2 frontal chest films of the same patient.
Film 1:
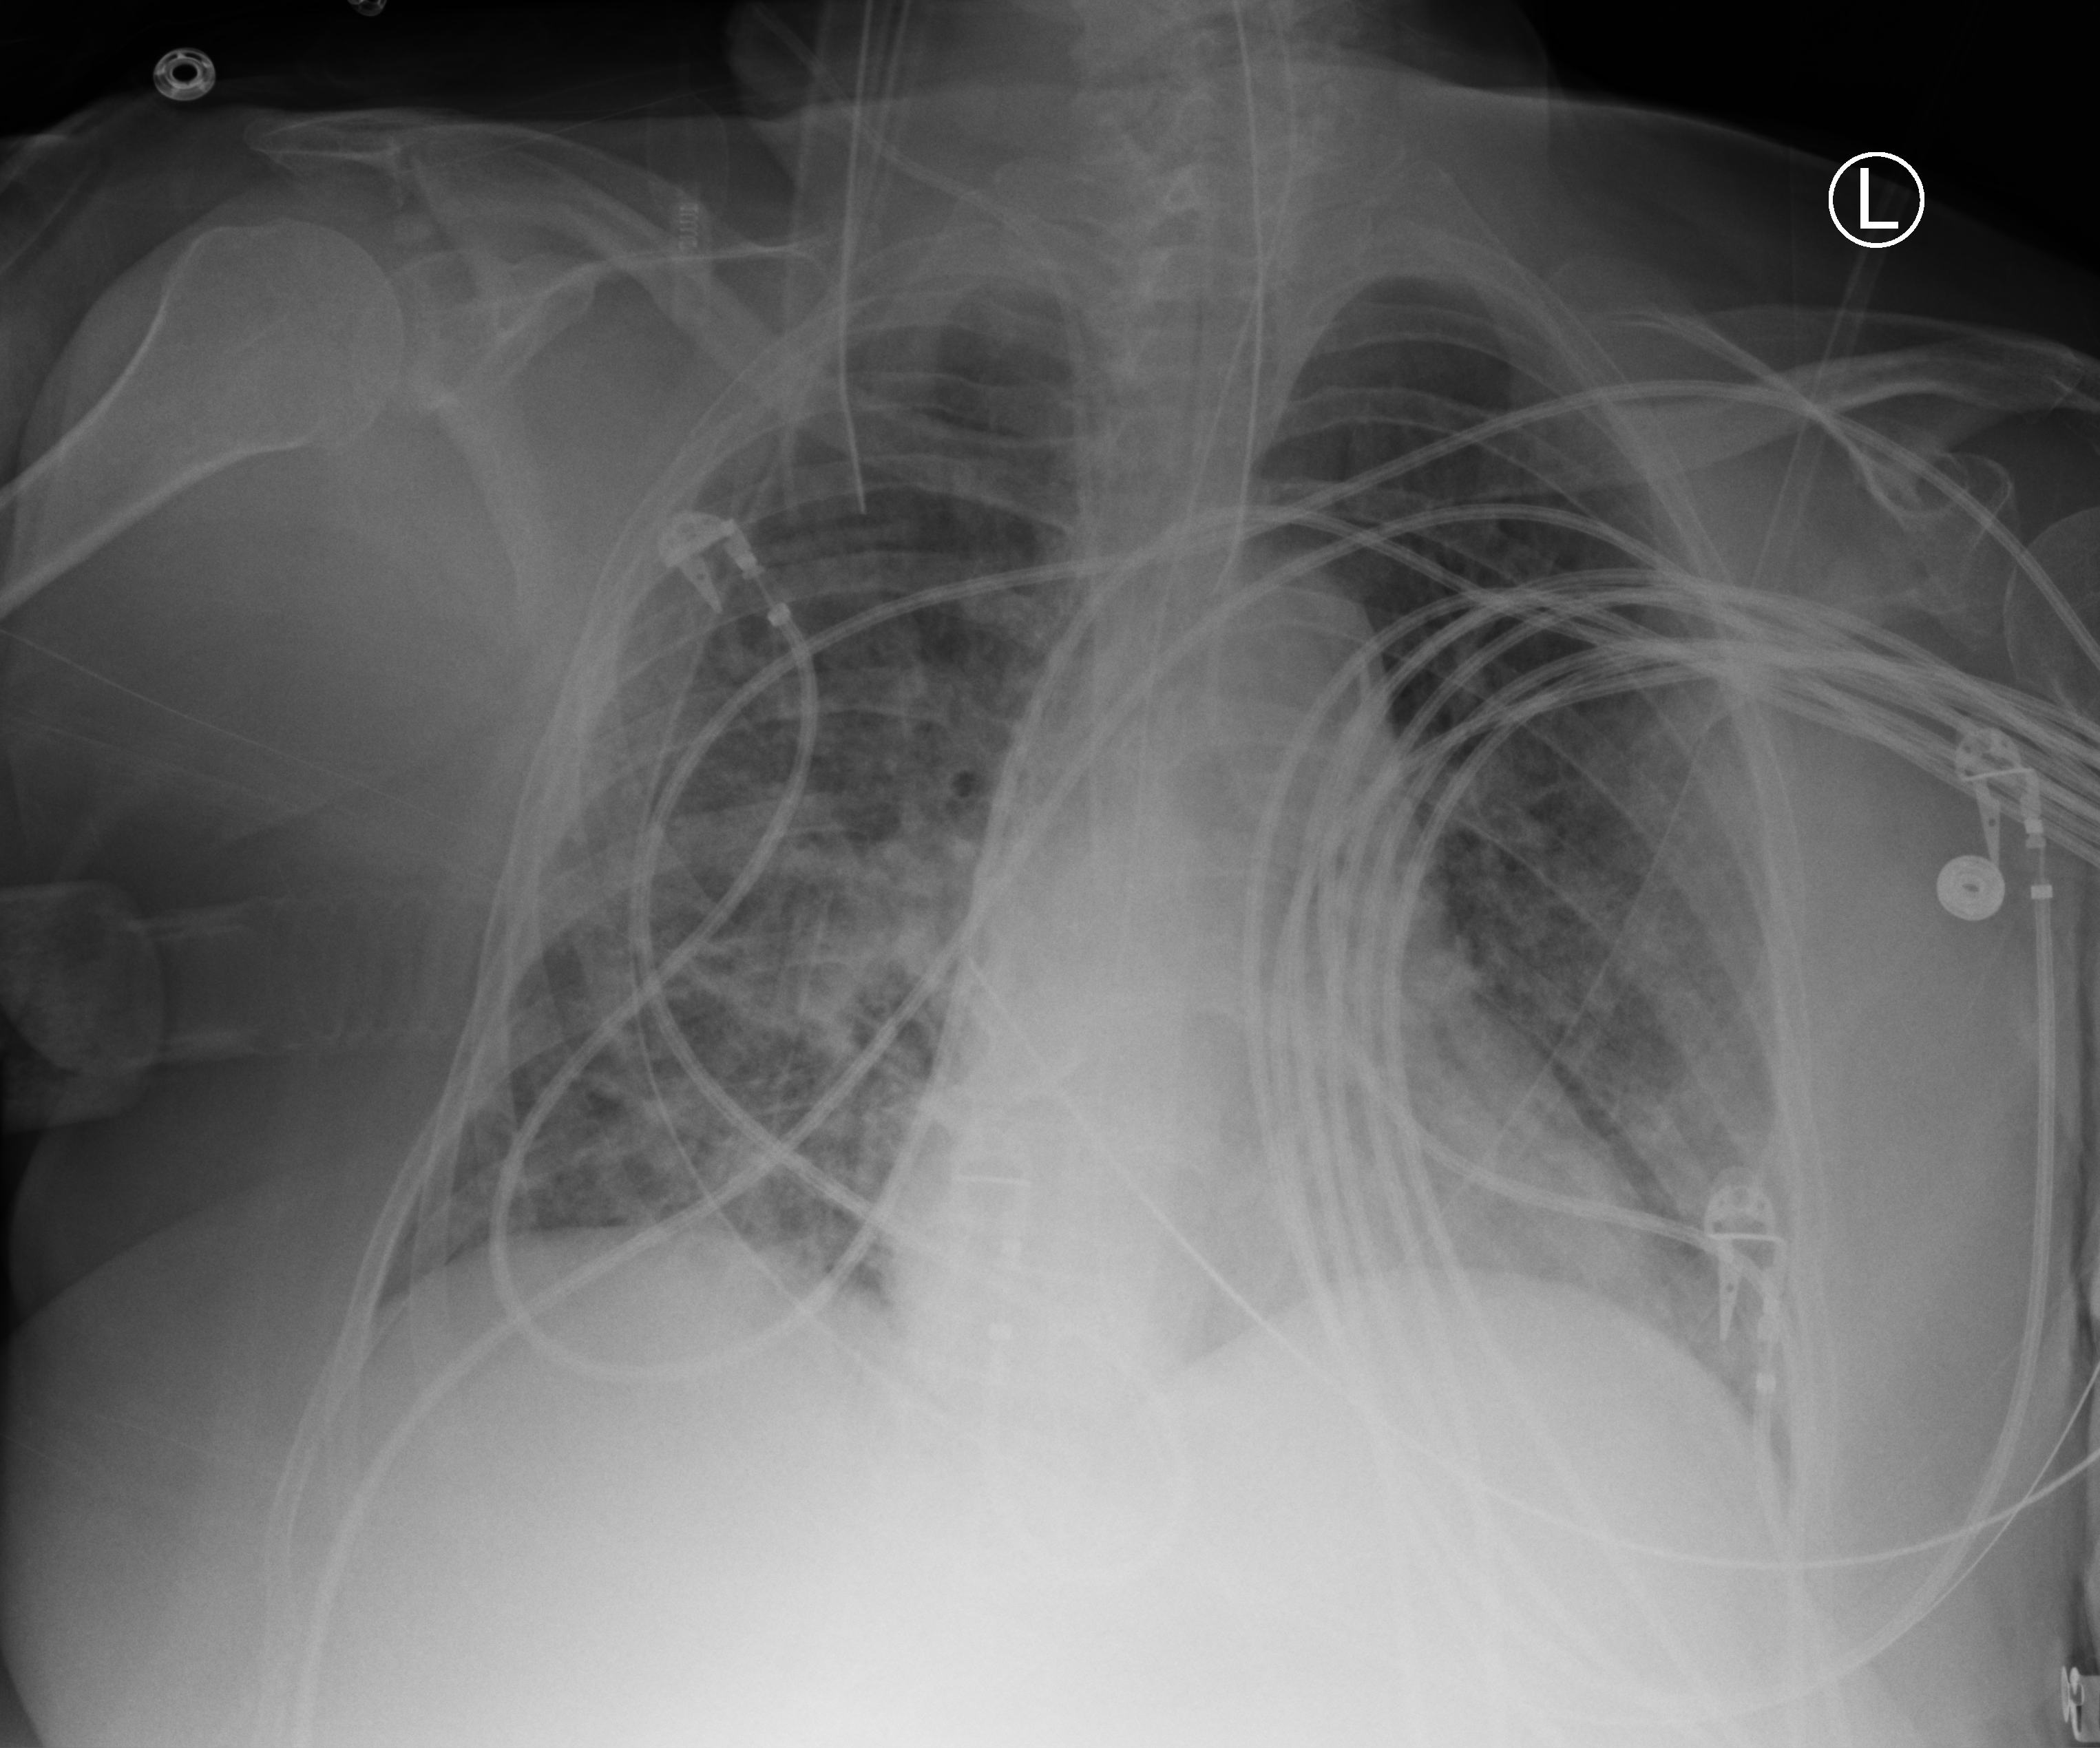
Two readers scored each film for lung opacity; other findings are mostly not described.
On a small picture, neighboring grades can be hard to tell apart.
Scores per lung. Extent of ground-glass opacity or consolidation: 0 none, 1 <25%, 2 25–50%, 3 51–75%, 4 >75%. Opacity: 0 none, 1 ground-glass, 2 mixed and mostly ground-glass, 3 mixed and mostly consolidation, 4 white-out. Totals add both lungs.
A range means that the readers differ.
Right lung extent 3, opacity 1–2; left lung extent 2–3, opacity 1–2. Mean totals: extent 5.5 of 8, opacity 3 of 8.
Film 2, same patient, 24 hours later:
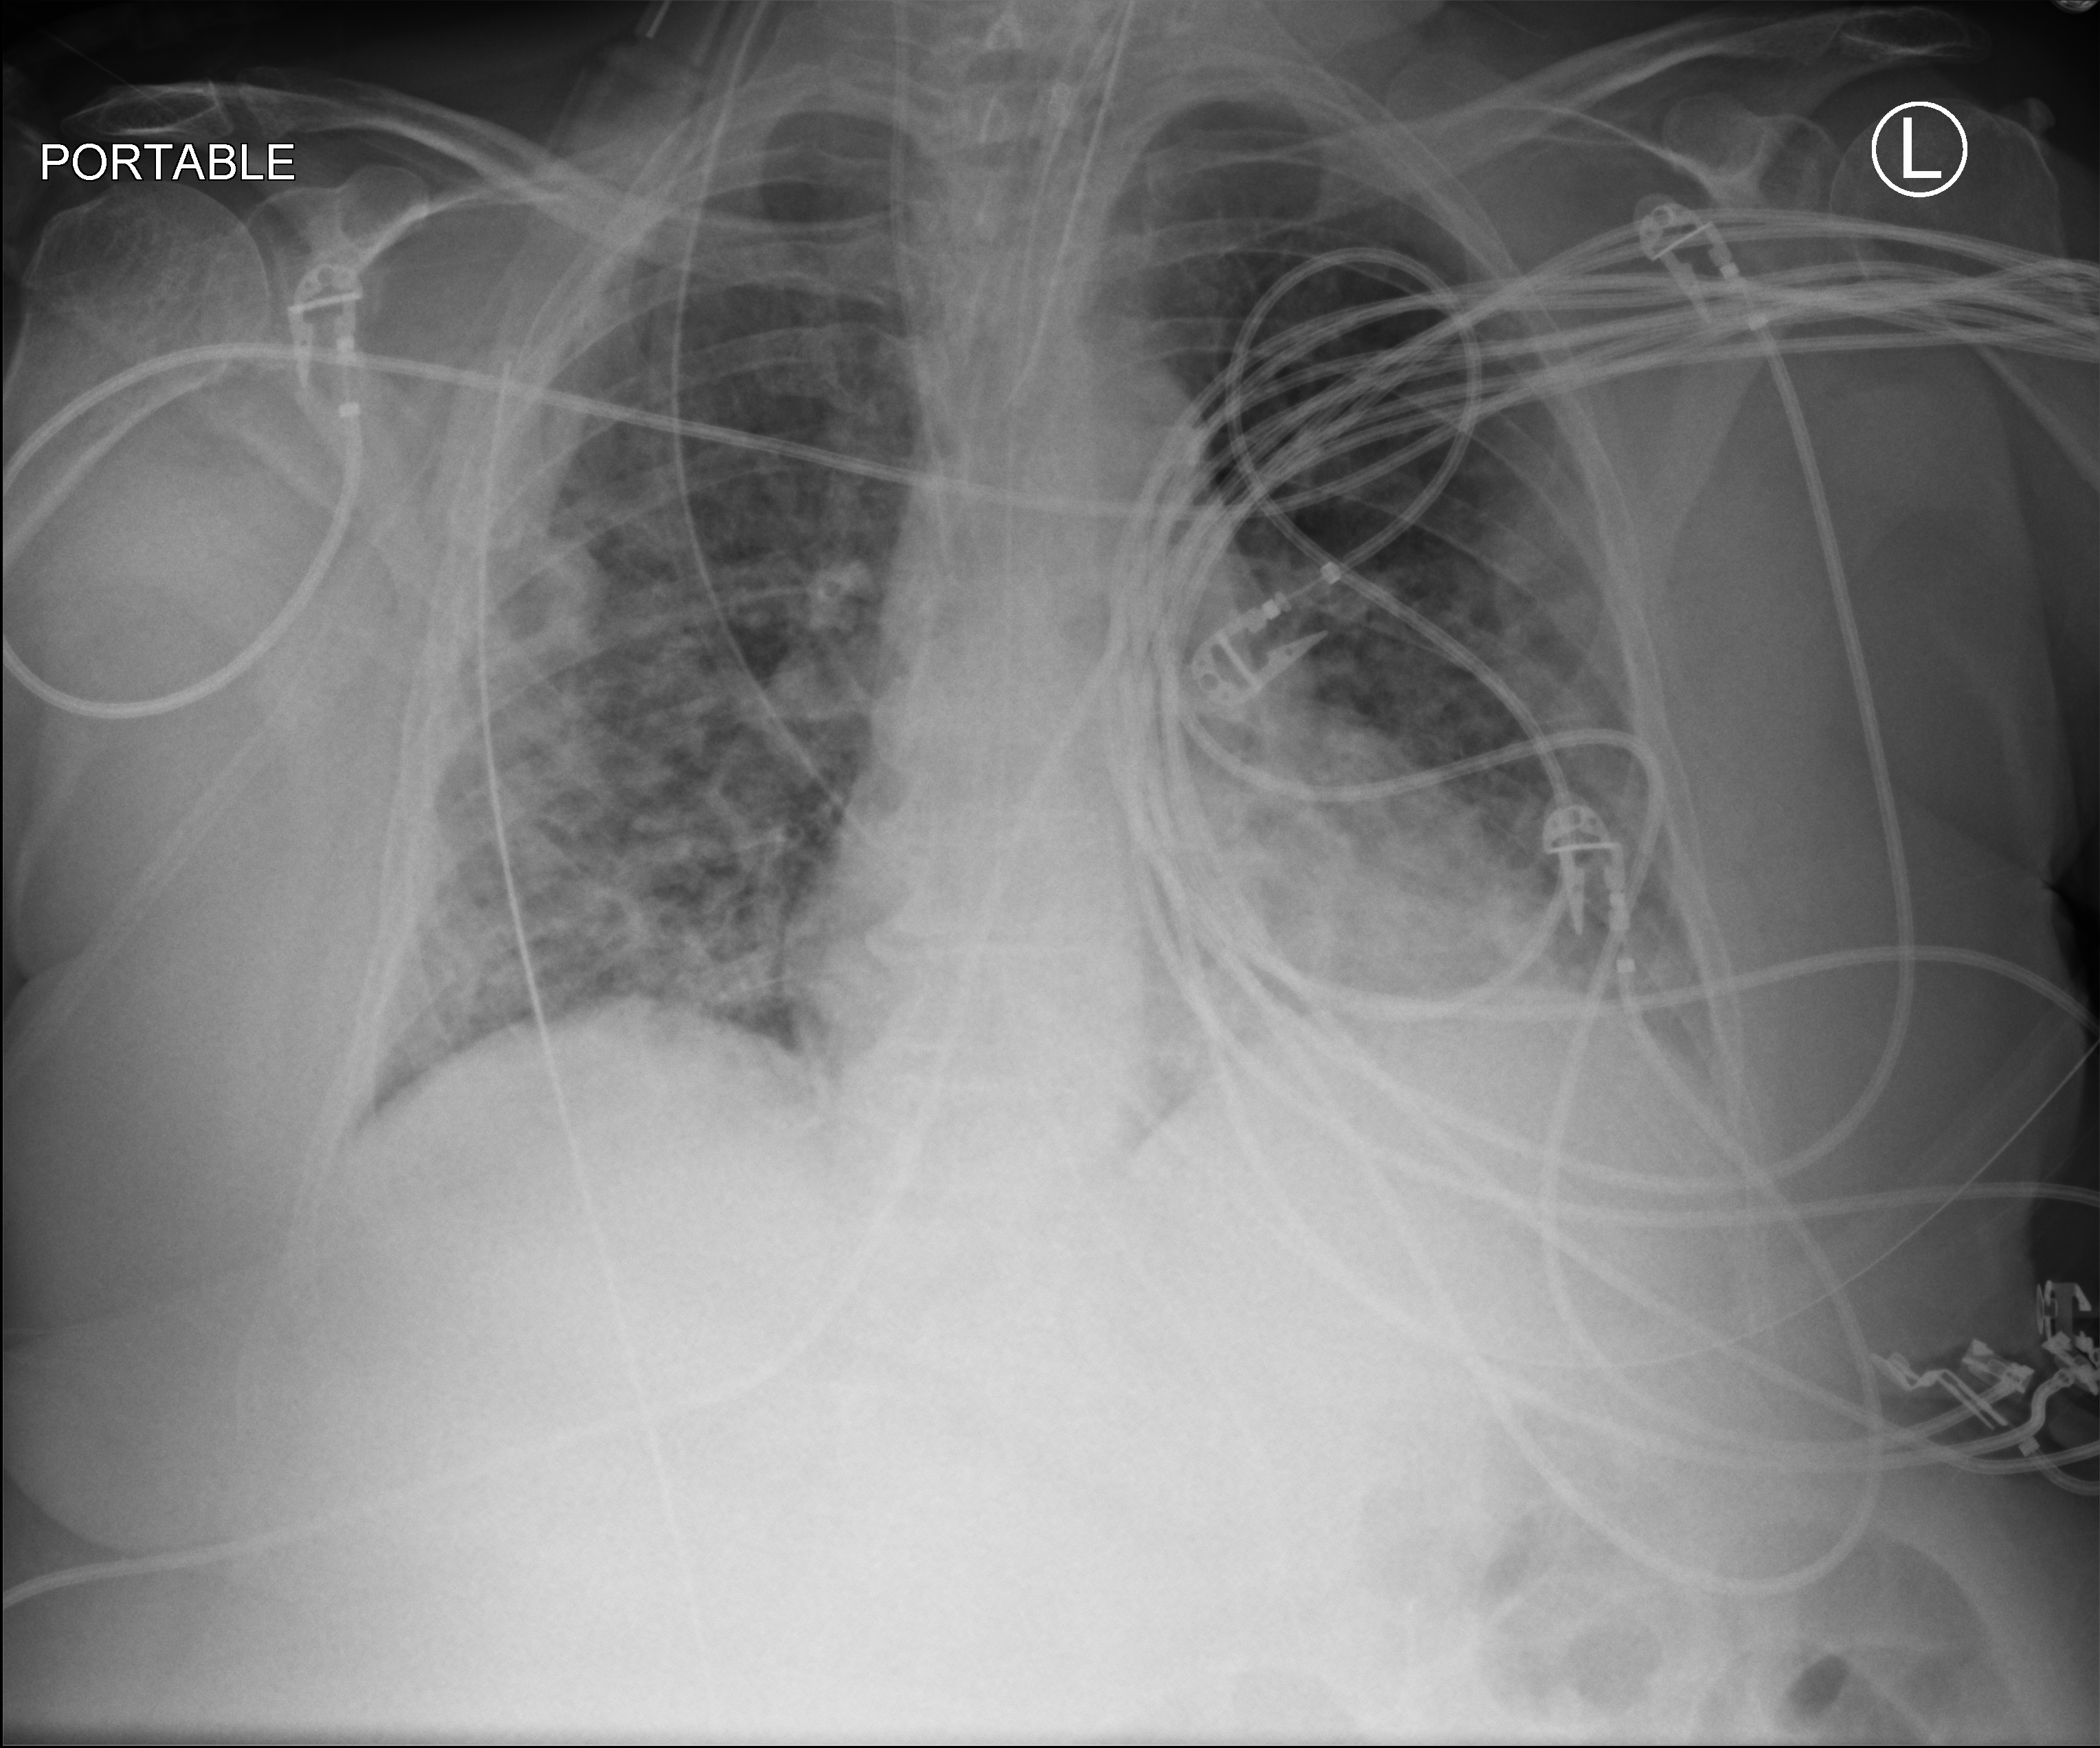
Right lung extent 2–3, opacity 1–2; left lung extent 2–3, opacity 1–2. Mean totals: extent 5 of 8, opacity 3 of 8.
Mean total extent fell from 5.5 of 8 on the first film to 5 on the last.